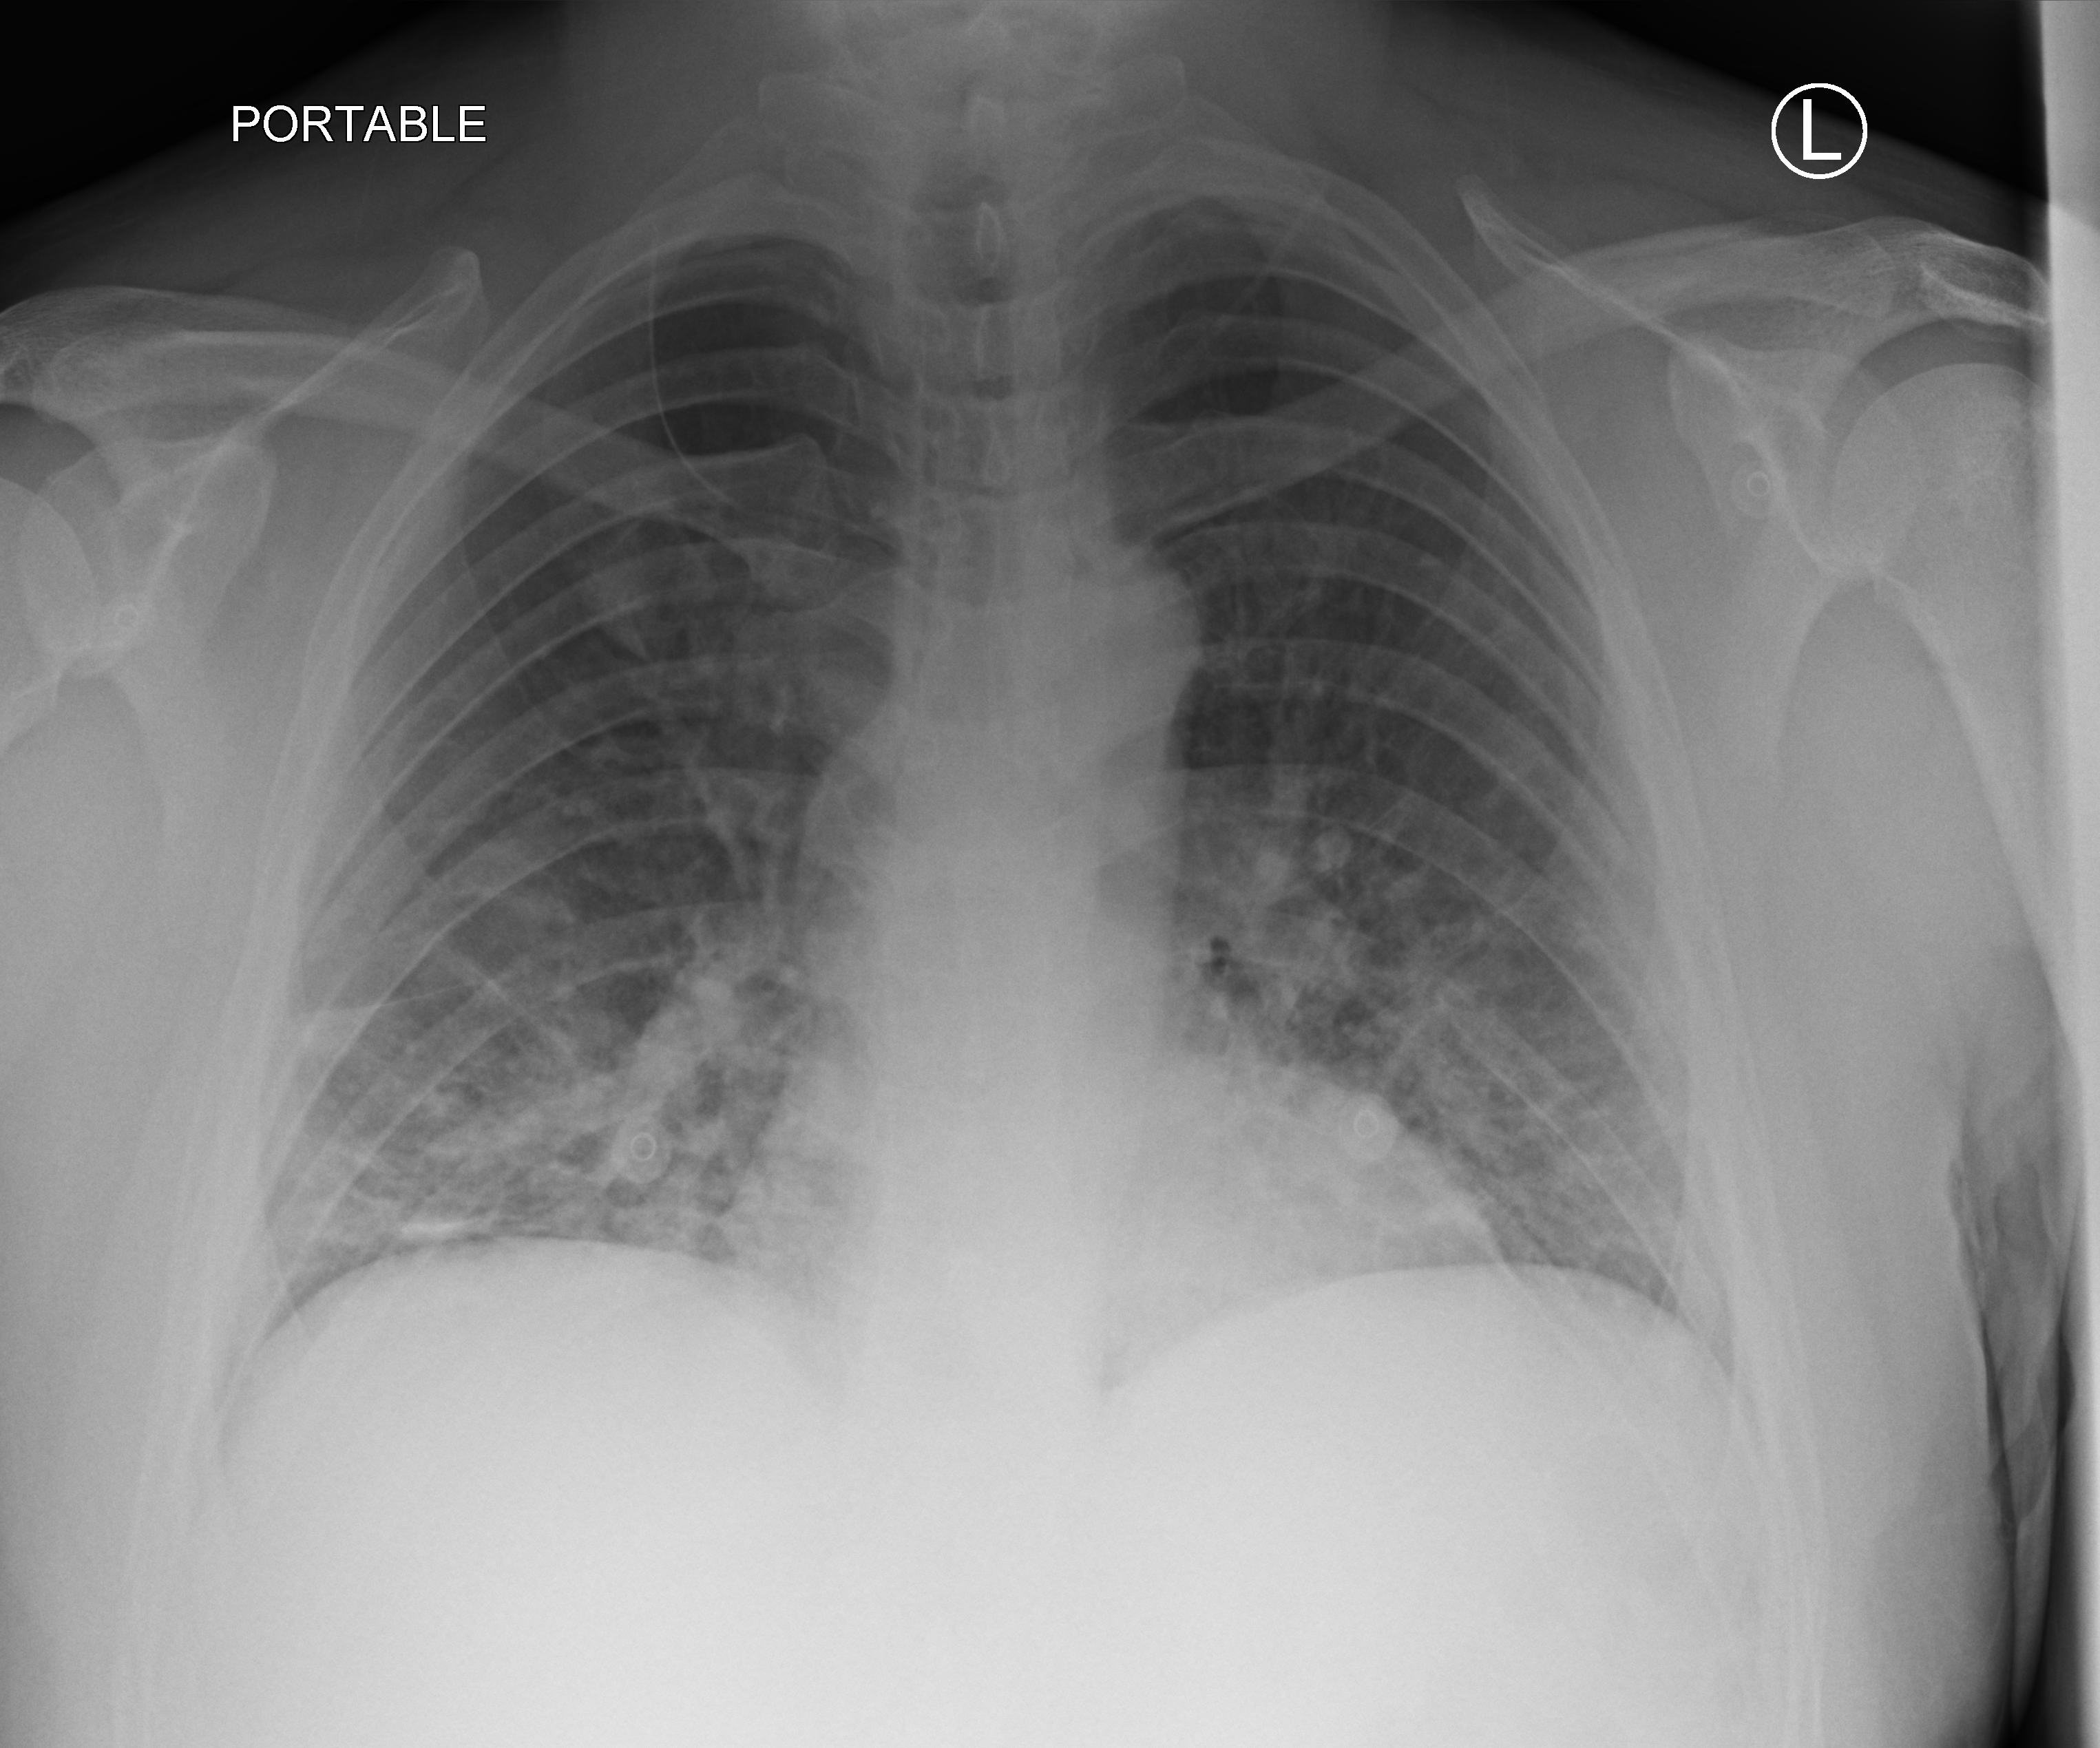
Chest X-ray, frontal view.
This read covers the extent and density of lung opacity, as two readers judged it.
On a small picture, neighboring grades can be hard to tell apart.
Right lung: mixed opacity, mostly ground-glass, involving up to 50% (readers differ). Left lung: mixed opacity, mostly ground-glass, involving up to 50% (readers differ).